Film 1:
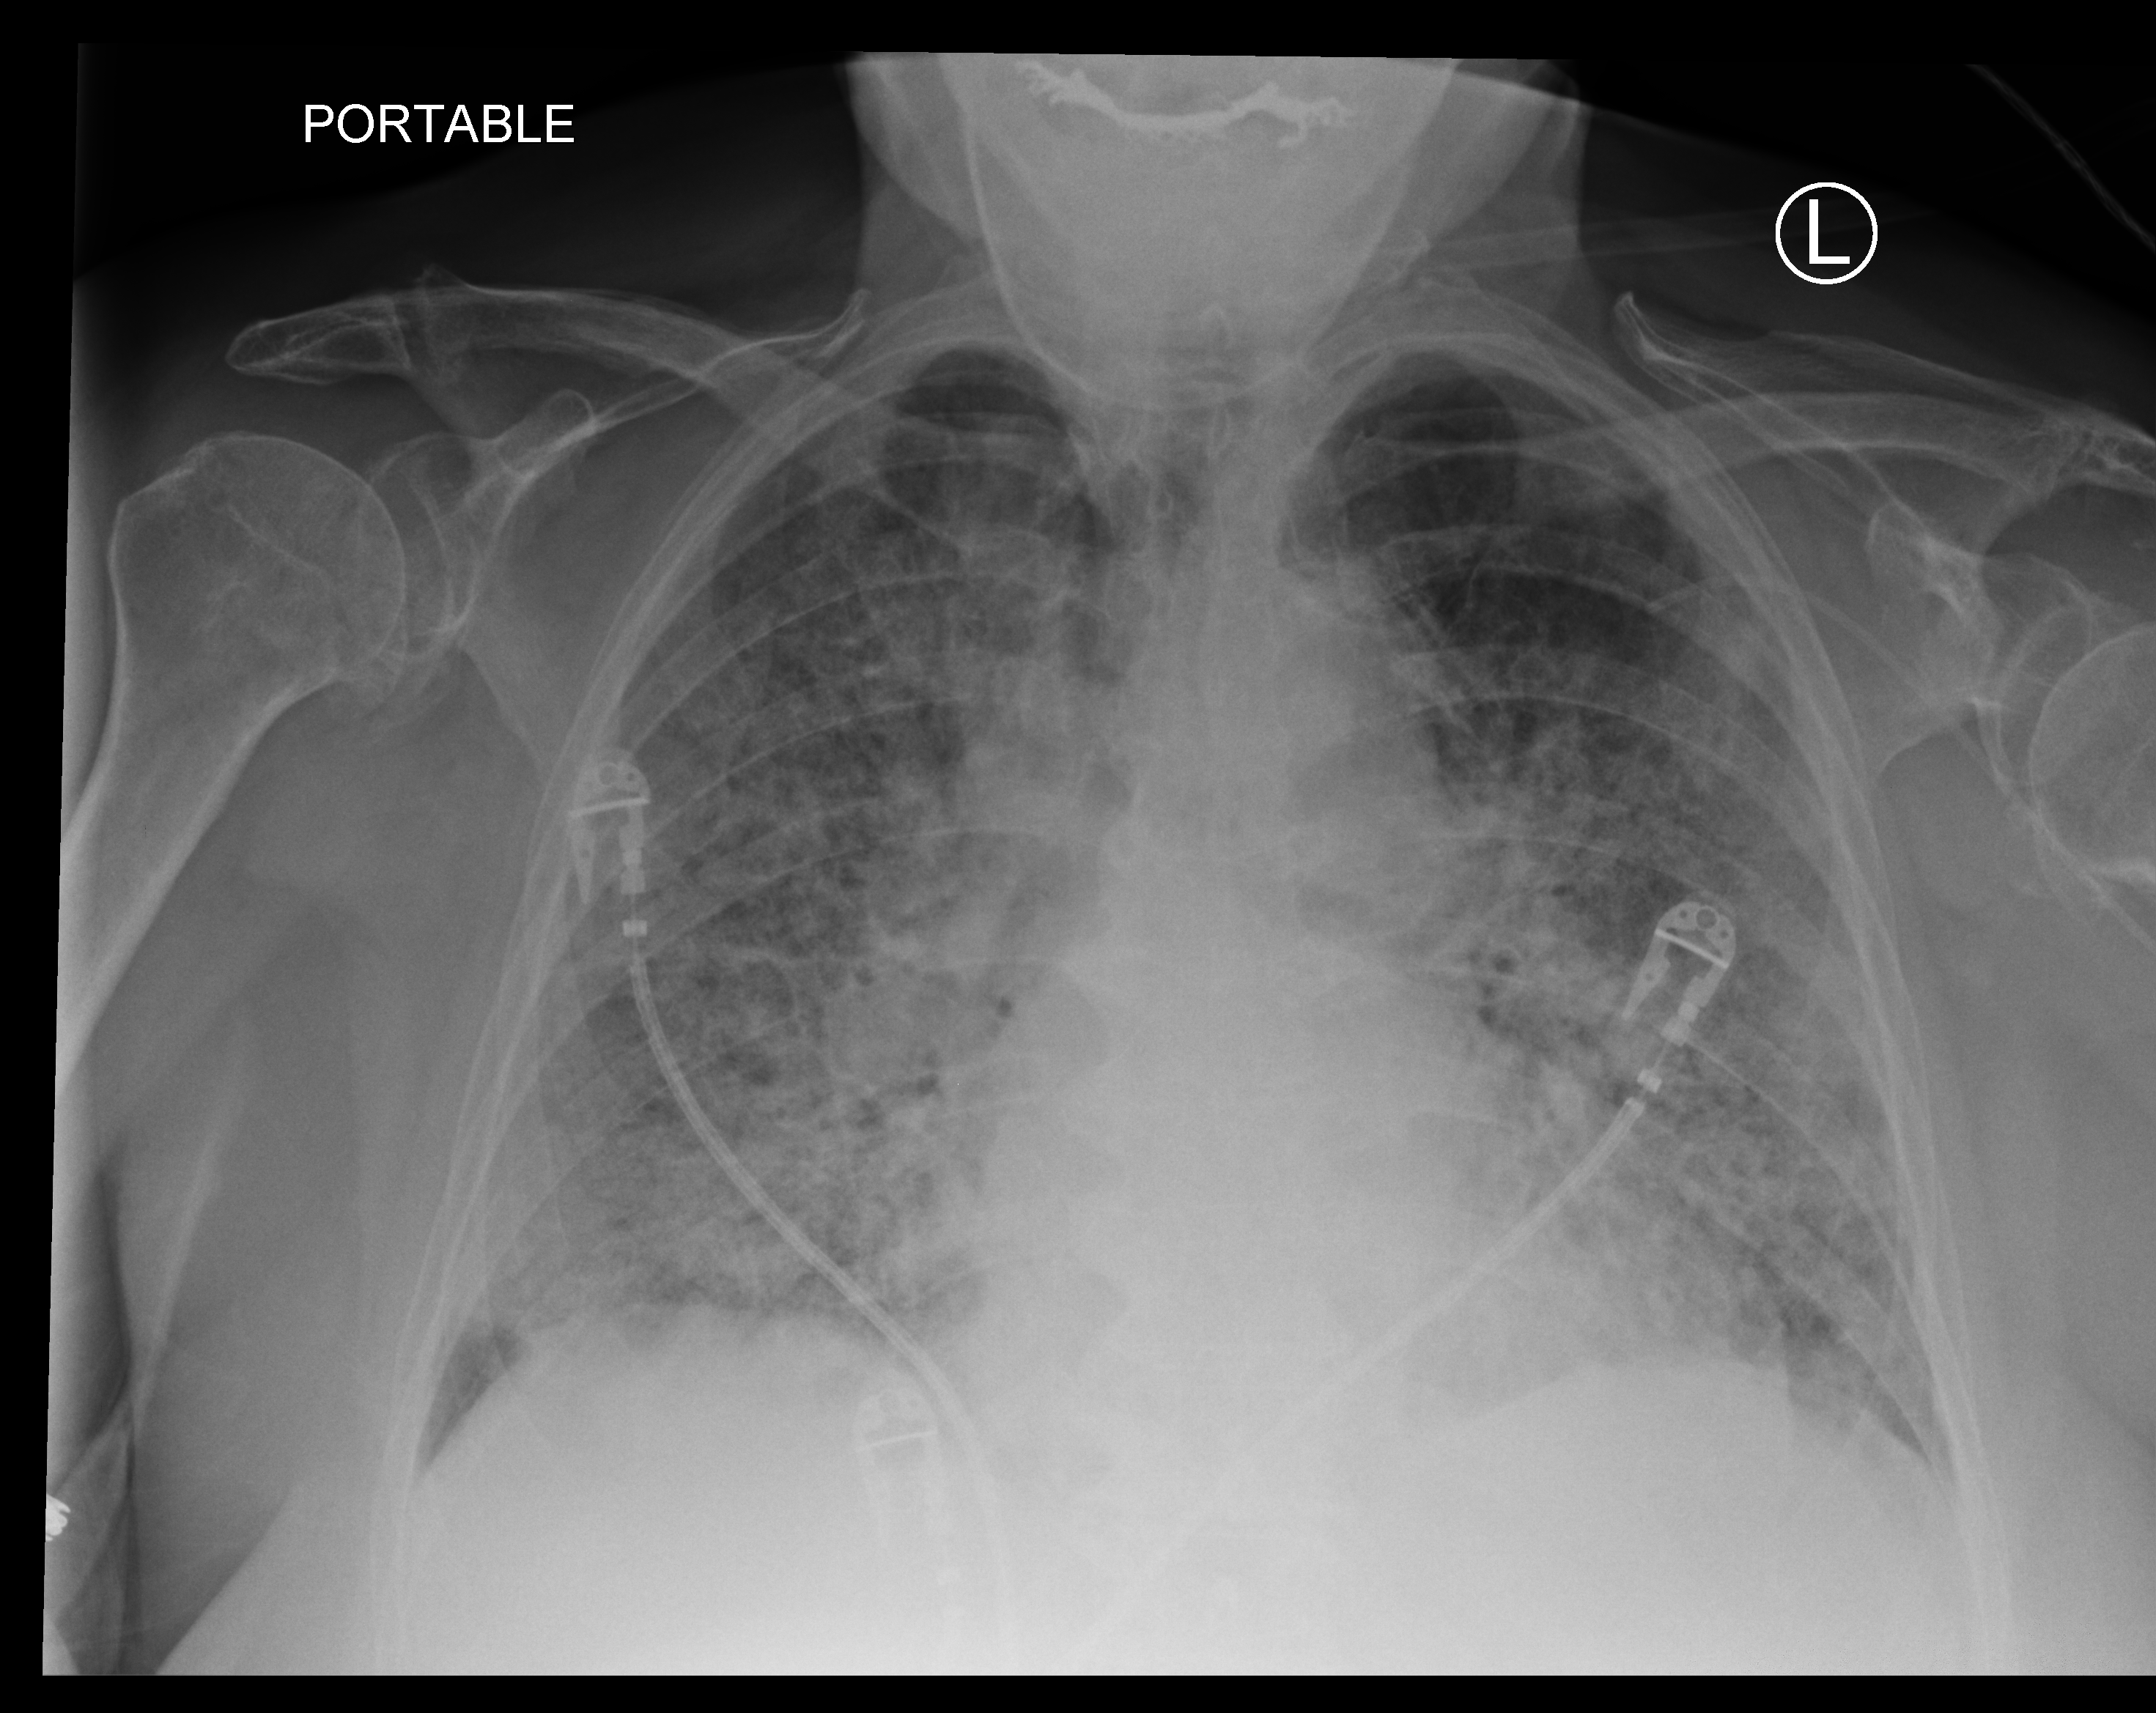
Chest X-ray, frontal view.
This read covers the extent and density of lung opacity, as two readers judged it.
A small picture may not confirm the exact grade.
Right lung: mixed opacity, mostly ground-glass, involving over 75%. Left lung: mixed opacity, mostly ground-glass, involving 51–100% (readers differ).
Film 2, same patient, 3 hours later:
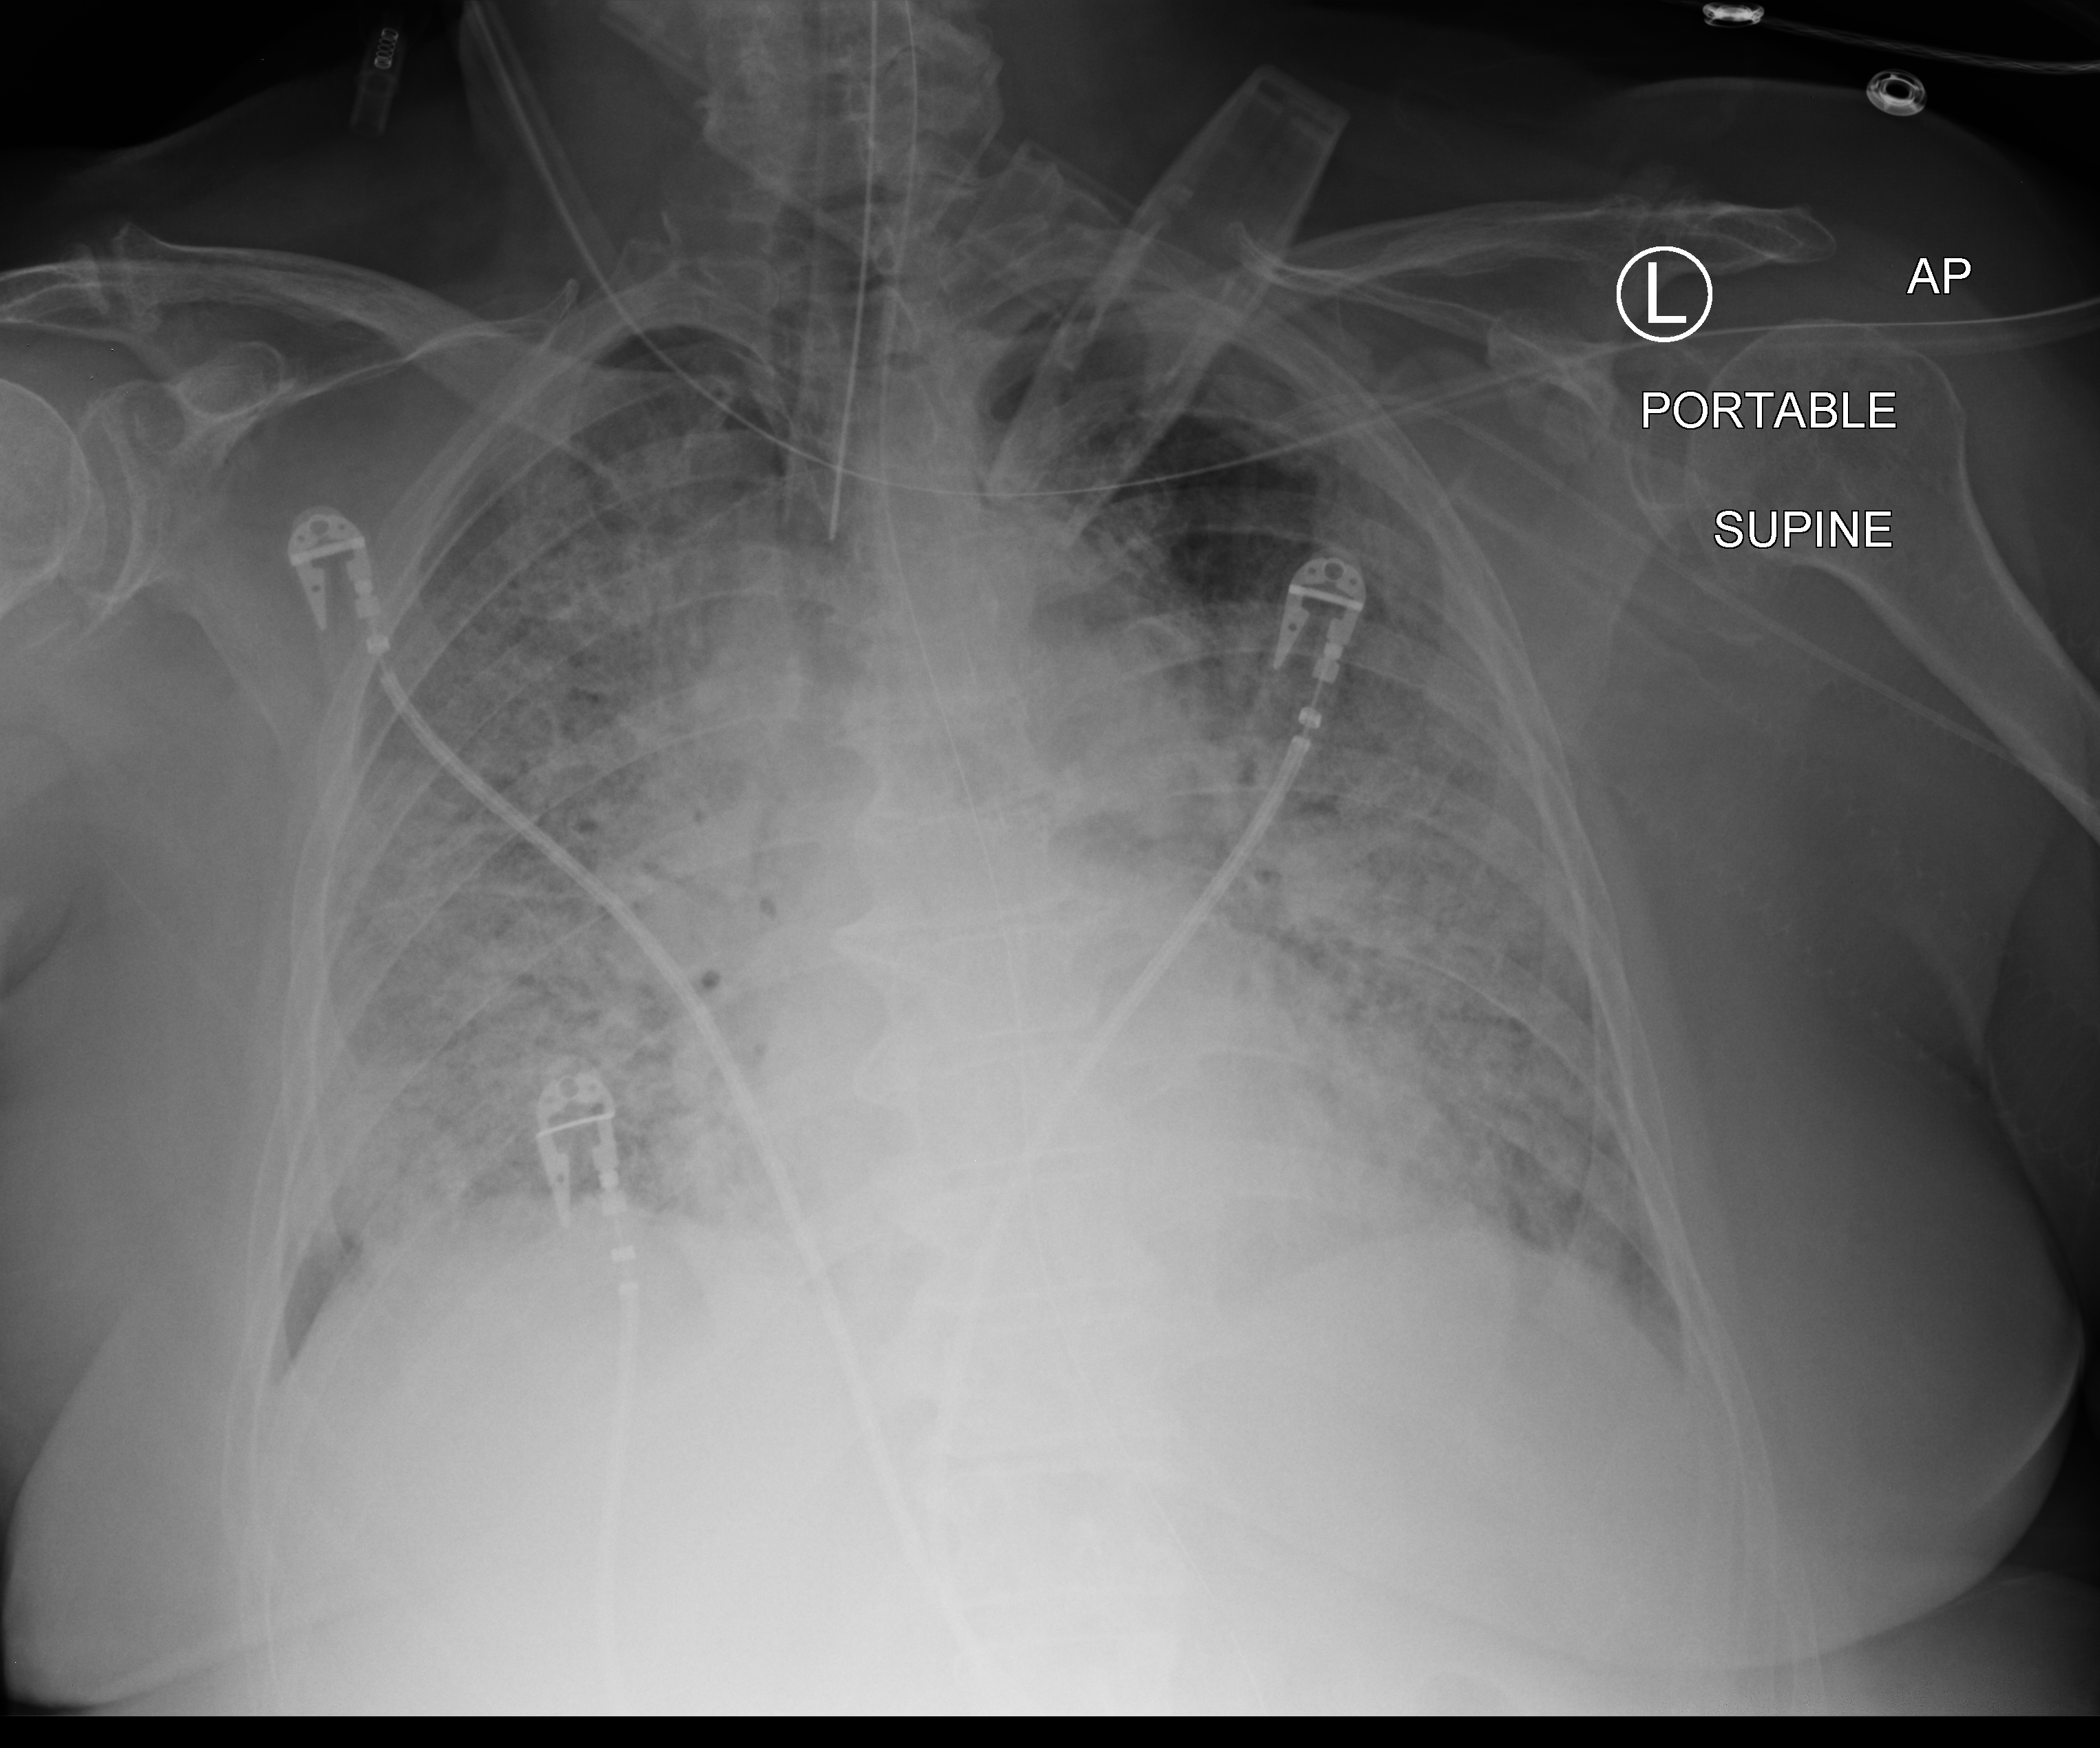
Right lung: mixed opacity, mostly consolidation, involving over 75%. Left lung: mixed opacity, mostly consolidation, involving 51–100% (readers differ).
Mean total extent is 7.5 of 8 on both the first and the last film.